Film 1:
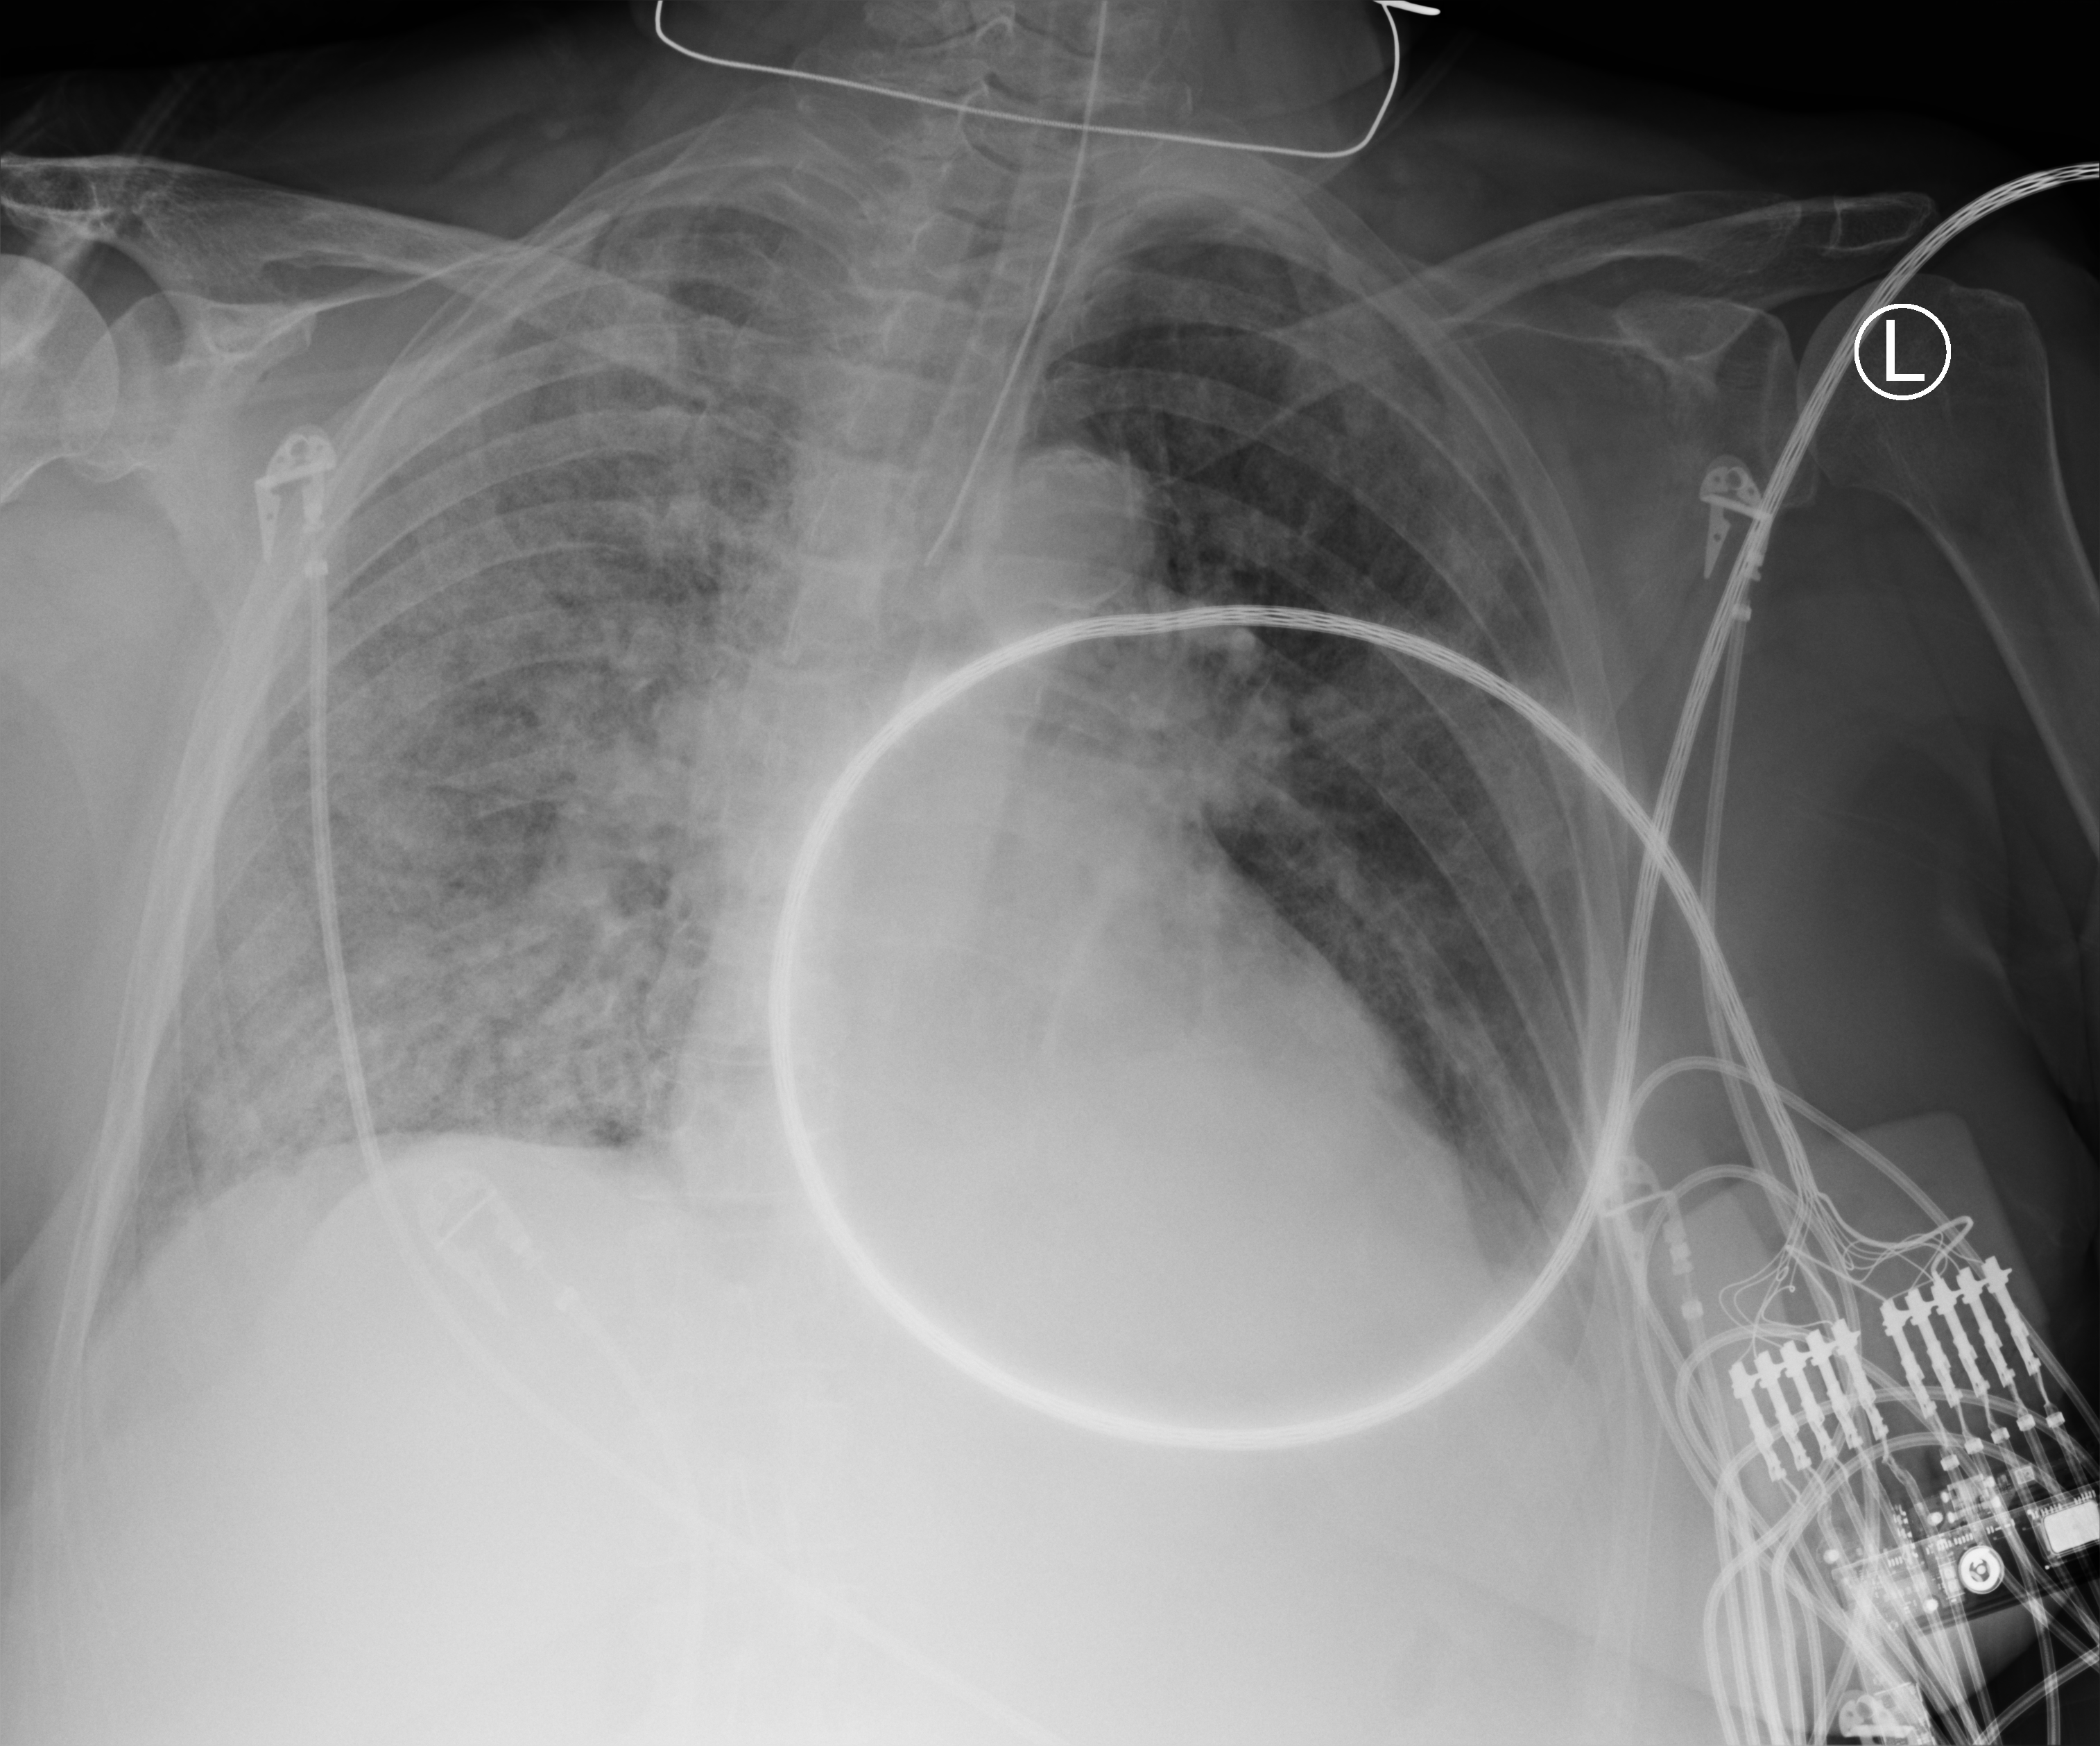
Frontal chest radiograph.
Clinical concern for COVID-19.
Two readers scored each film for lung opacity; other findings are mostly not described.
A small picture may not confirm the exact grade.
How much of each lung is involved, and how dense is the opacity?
Right lung: mixed opacity, mostly consolidation, involving over 75%. Left lung: one reader saw mixed opacity, mostly ground-glass, involving 25–50%; the other saw mixed opacity, mostly ground-glass, involving over 75%.
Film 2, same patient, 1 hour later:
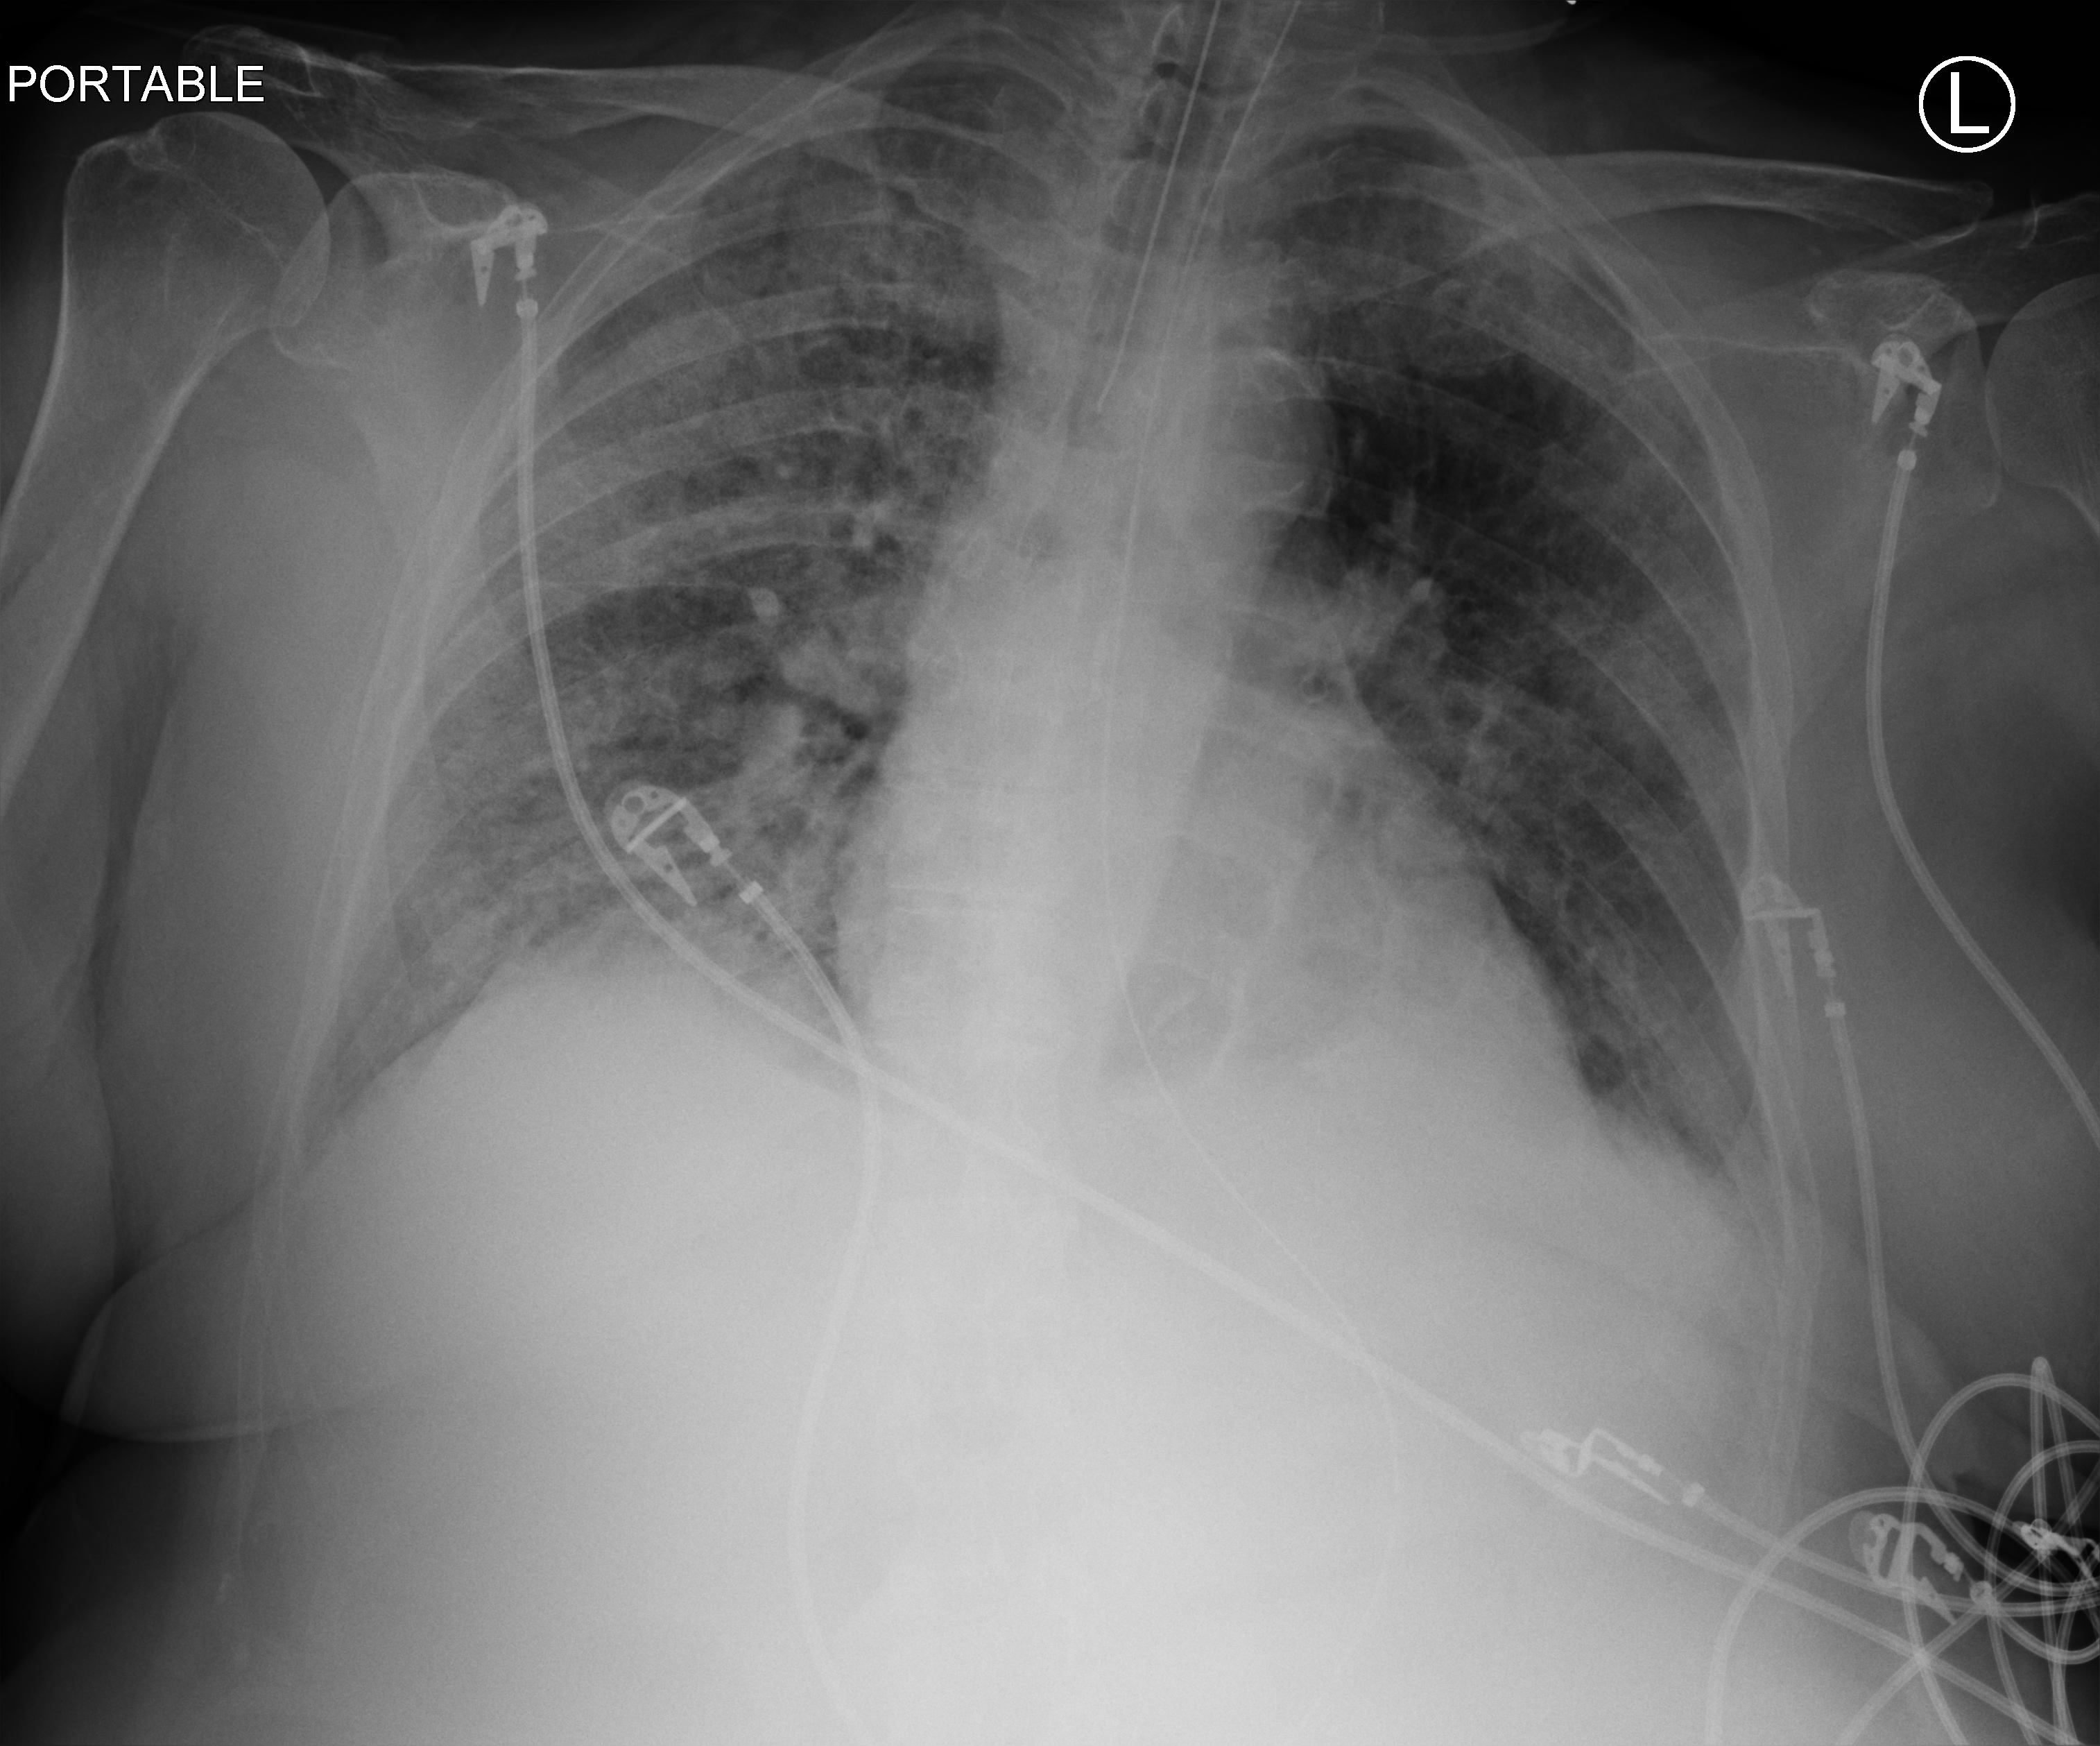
Right lung: mixed opacity, mostly ground-glass, involving over 75%. Left lung: one reader saw mixed opacity, mostly ground-glass, involving 25–50%; the other saw mixed opacity, mostly ground-glass, involving over 75%.
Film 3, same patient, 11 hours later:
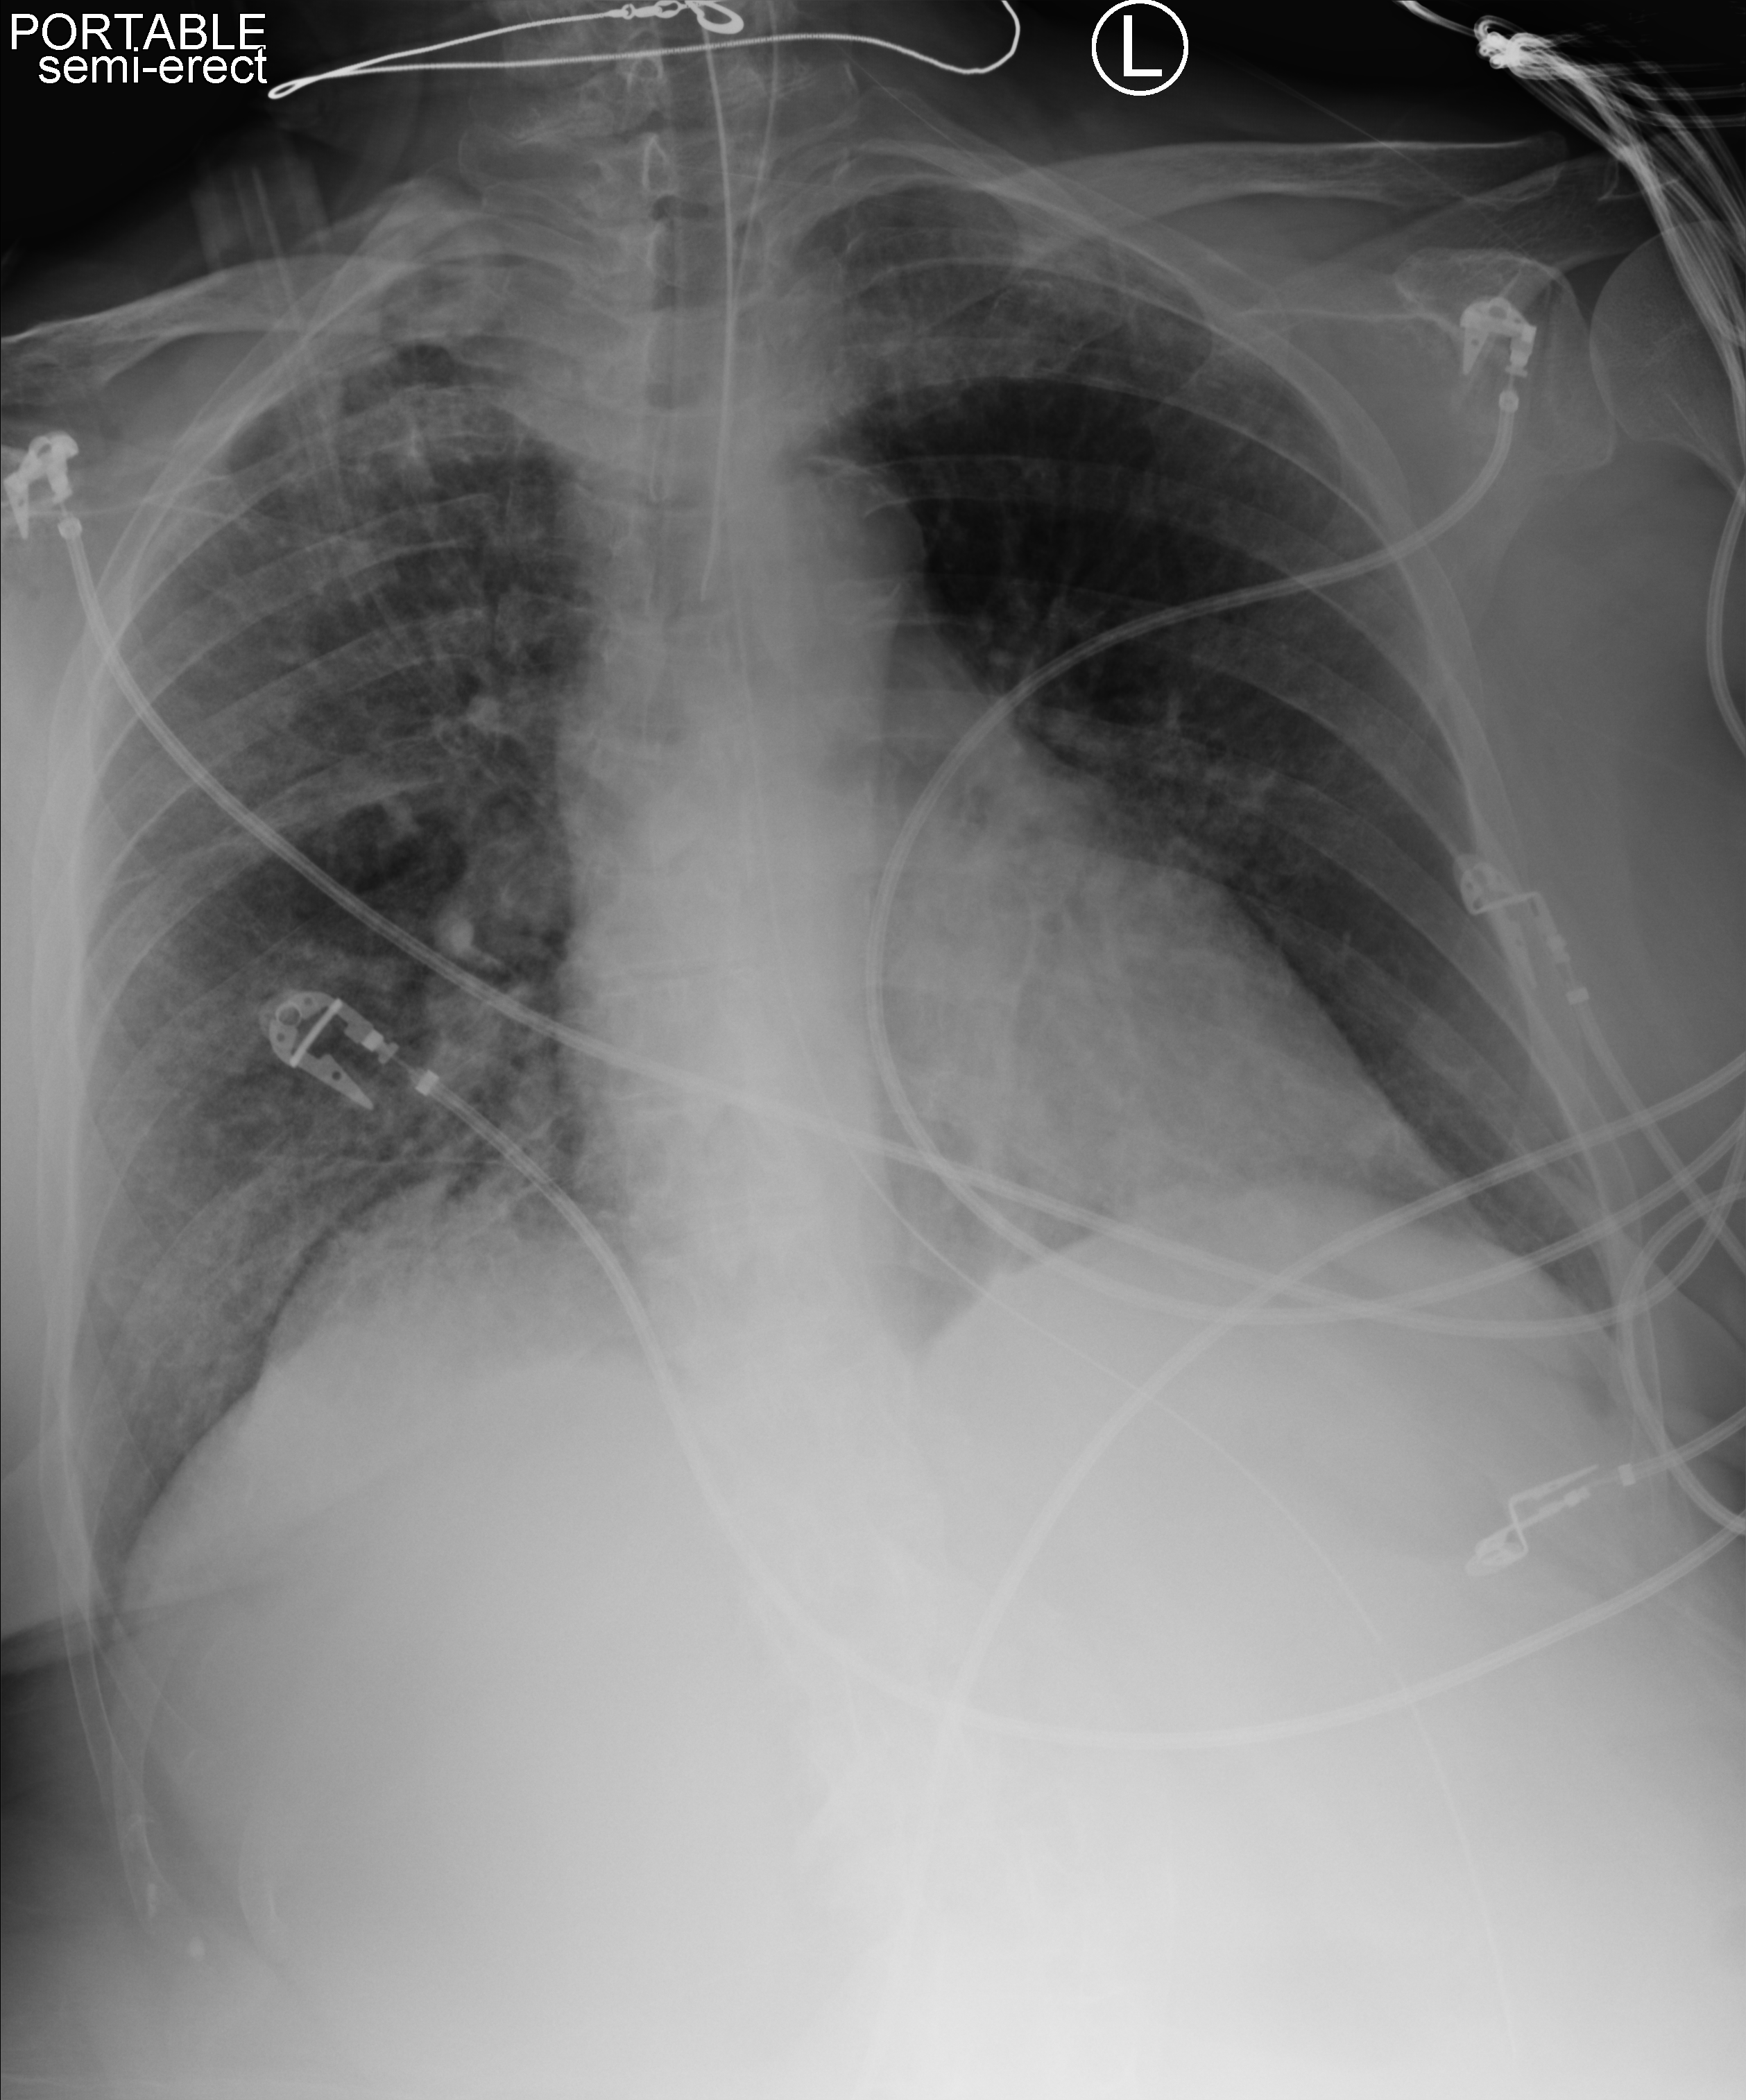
Right lung: mixed opacity, mostly ground-glass, involving over 75%. Left lung: one reader saw ground-glass opacity, involving 25–50%; the other saw mixed opacity, mostly ground-glass, involving 51–75%.
Mean total extent fell from 7 of 8 on the first film to 6.5 on the last.